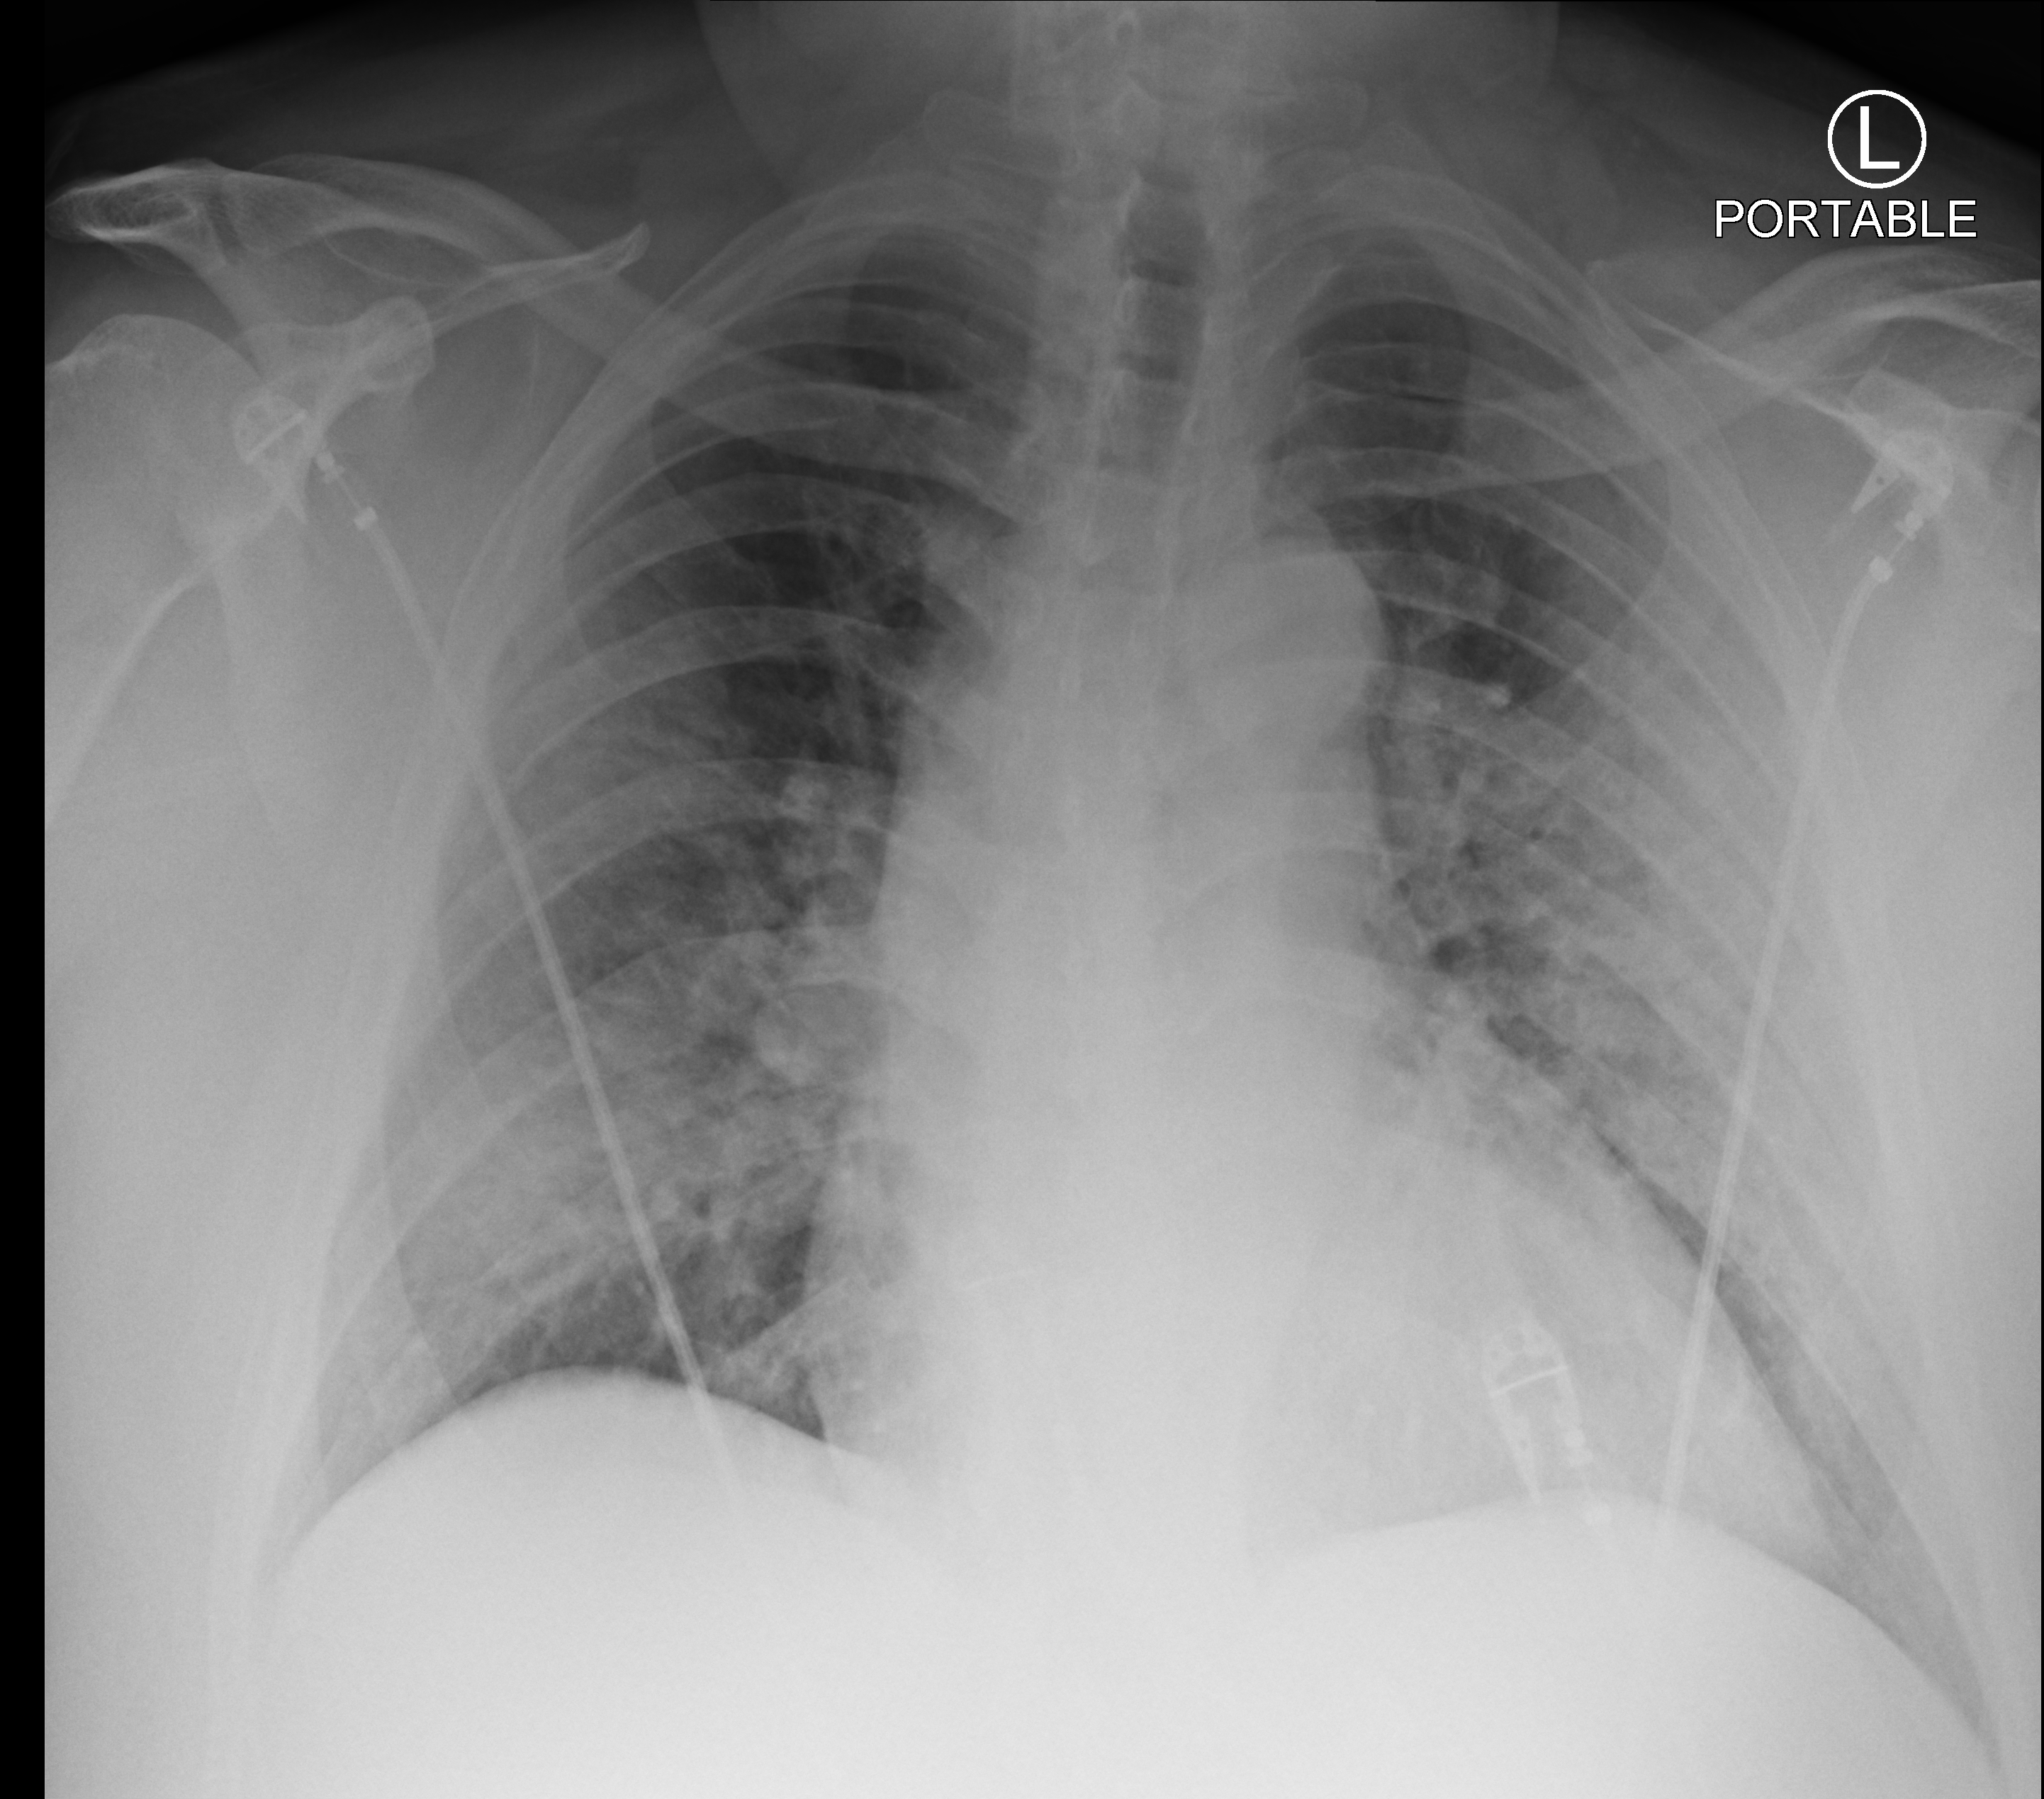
Frontal chest film.
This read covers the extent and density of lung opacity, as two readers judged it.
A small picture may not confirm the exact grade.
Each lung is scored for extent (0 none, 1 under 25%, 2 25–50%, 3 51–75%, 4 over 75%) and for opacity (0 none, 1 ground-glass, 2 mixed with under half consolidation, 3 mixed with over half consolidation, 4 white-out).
Reader 1: extent right 3, left 3 (total 6); opacity right 2, left 3 (total 5).
Reader 2: extent right 3, left 3 (total 6); opacity right 2, left 3 (total 5).